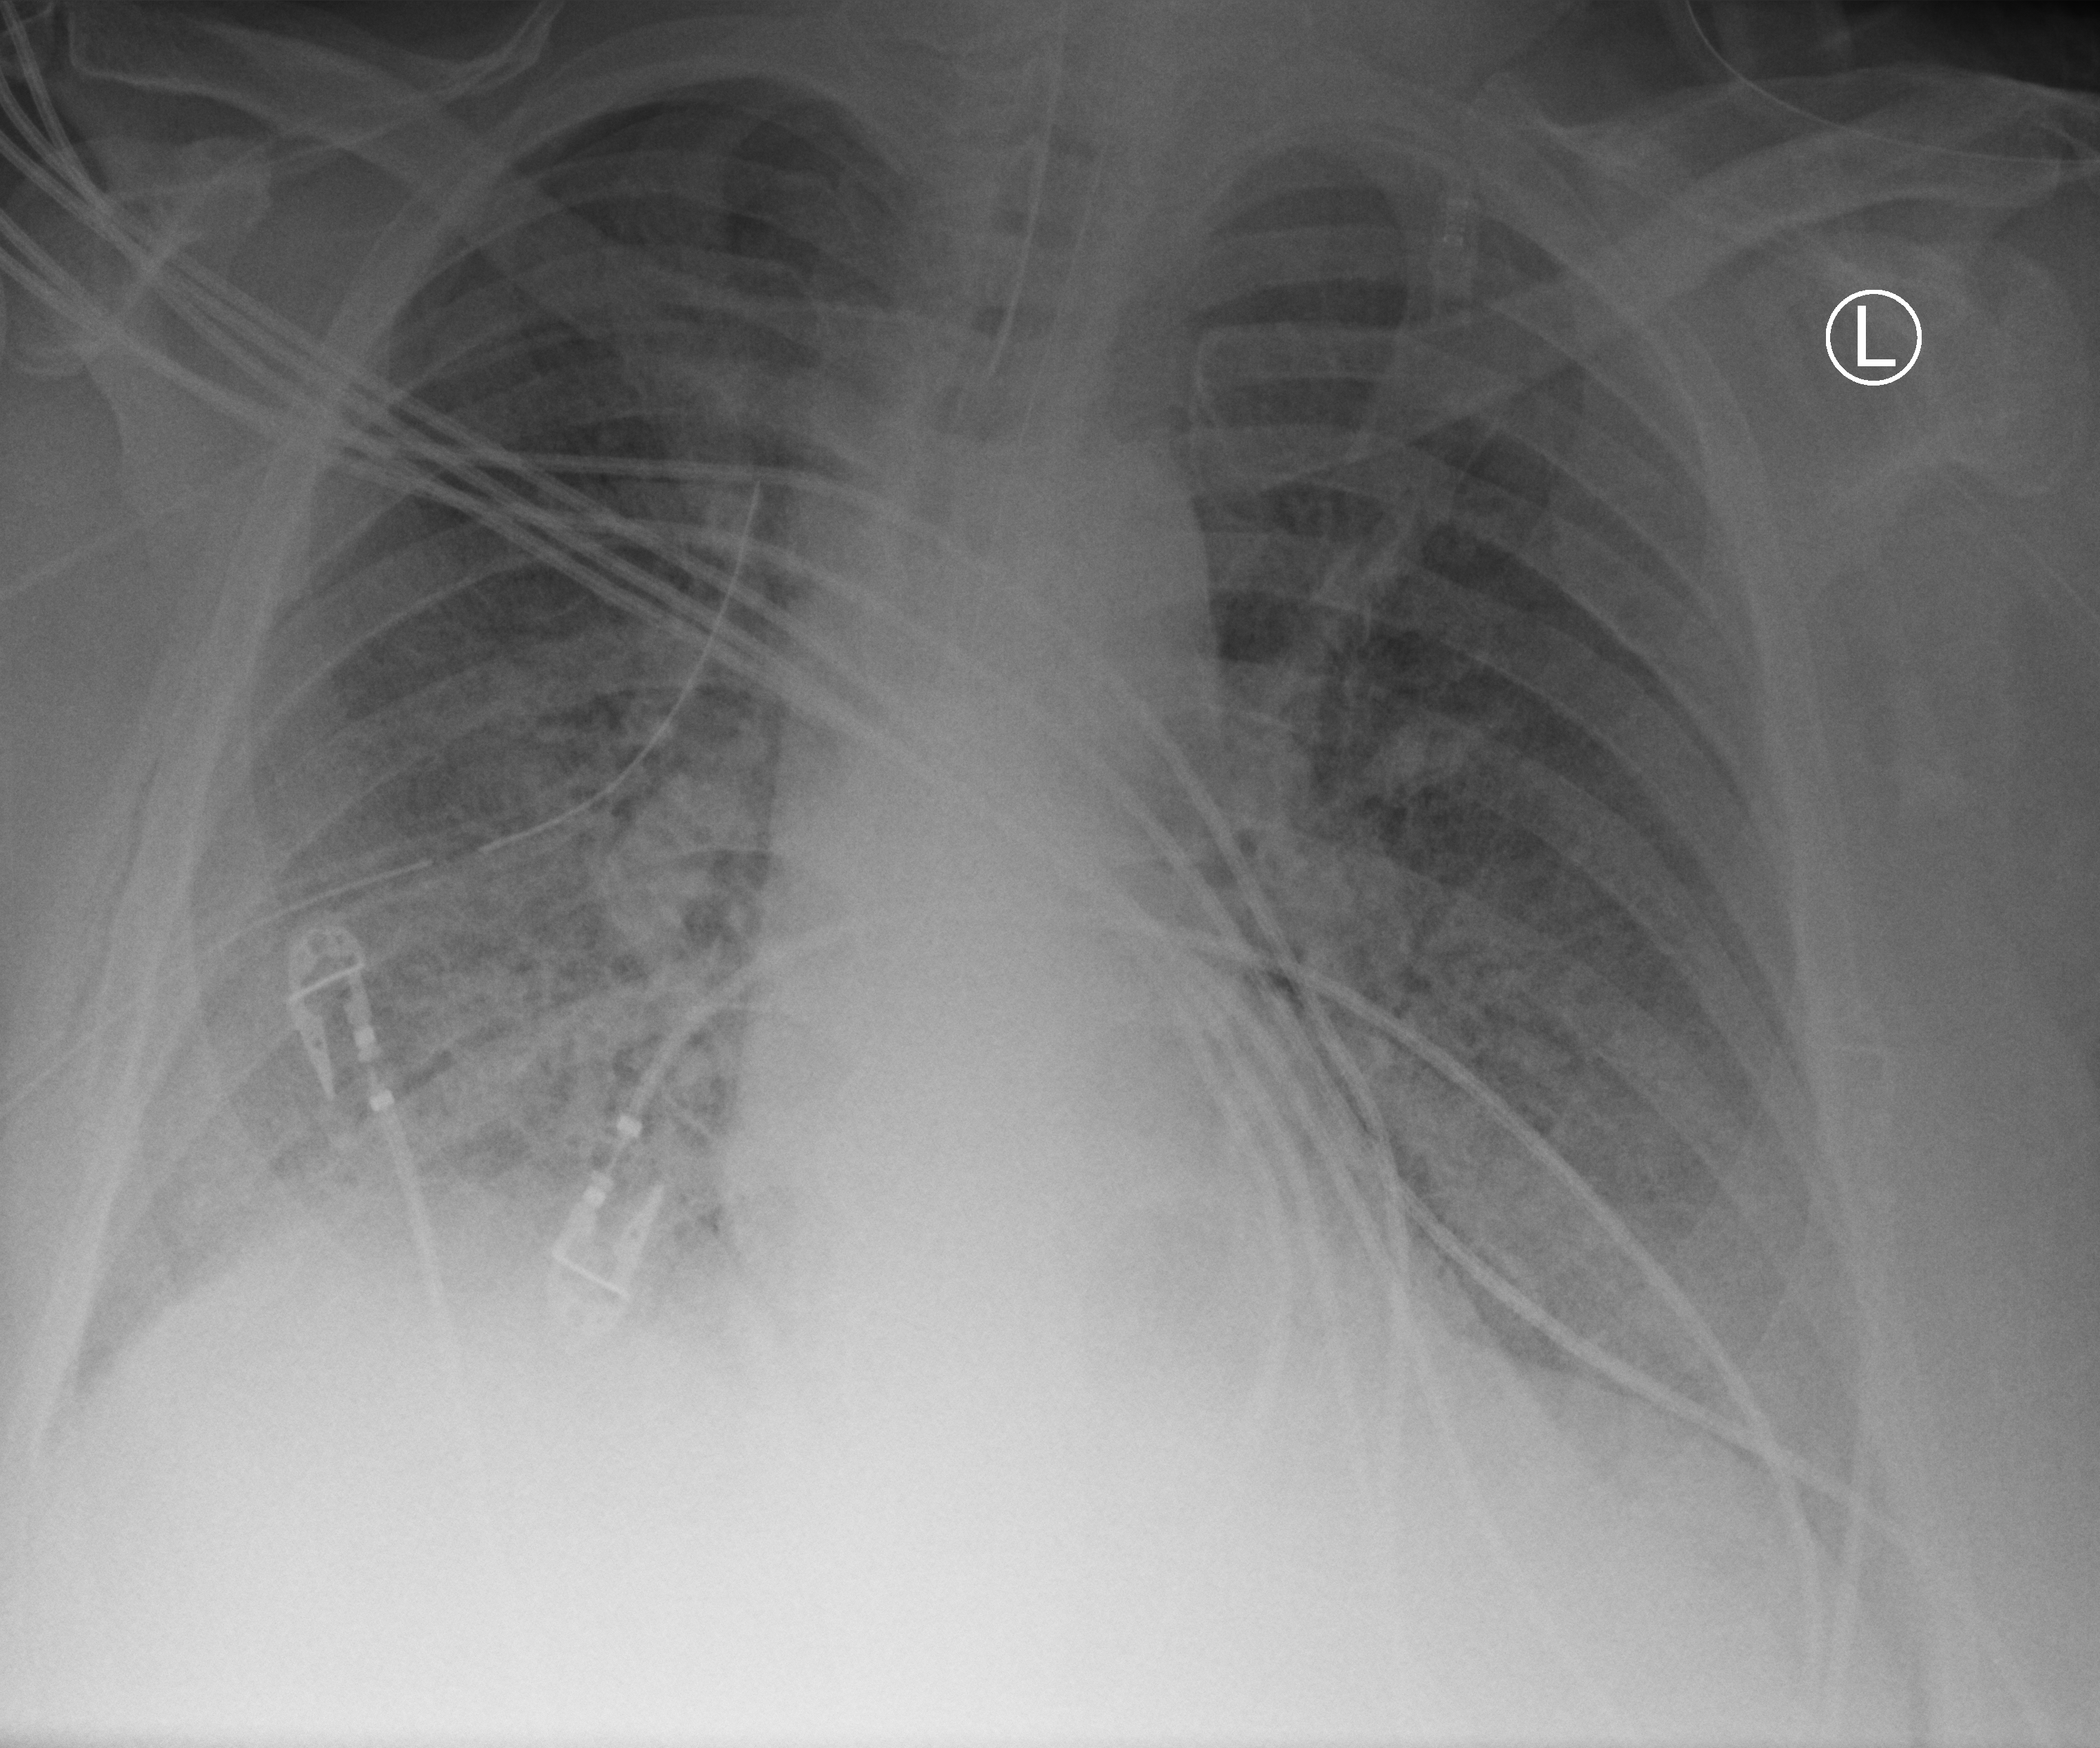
Frontal chest radiograph.
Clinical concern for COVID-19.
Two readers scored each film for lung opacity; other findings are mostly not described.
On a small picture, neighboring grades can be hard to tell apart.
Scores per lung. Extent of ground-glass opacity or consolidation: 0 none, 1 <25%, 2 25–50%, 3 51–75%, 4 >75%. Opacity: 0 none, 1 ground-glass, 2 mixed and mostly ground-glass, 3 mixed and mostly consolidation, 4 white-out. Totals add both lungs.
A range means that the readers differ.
Right lung extent 4, opacity 3; left lung extent 4, opacity 3. Mean totals: extent 8 of 8, opacity 6 of 8.